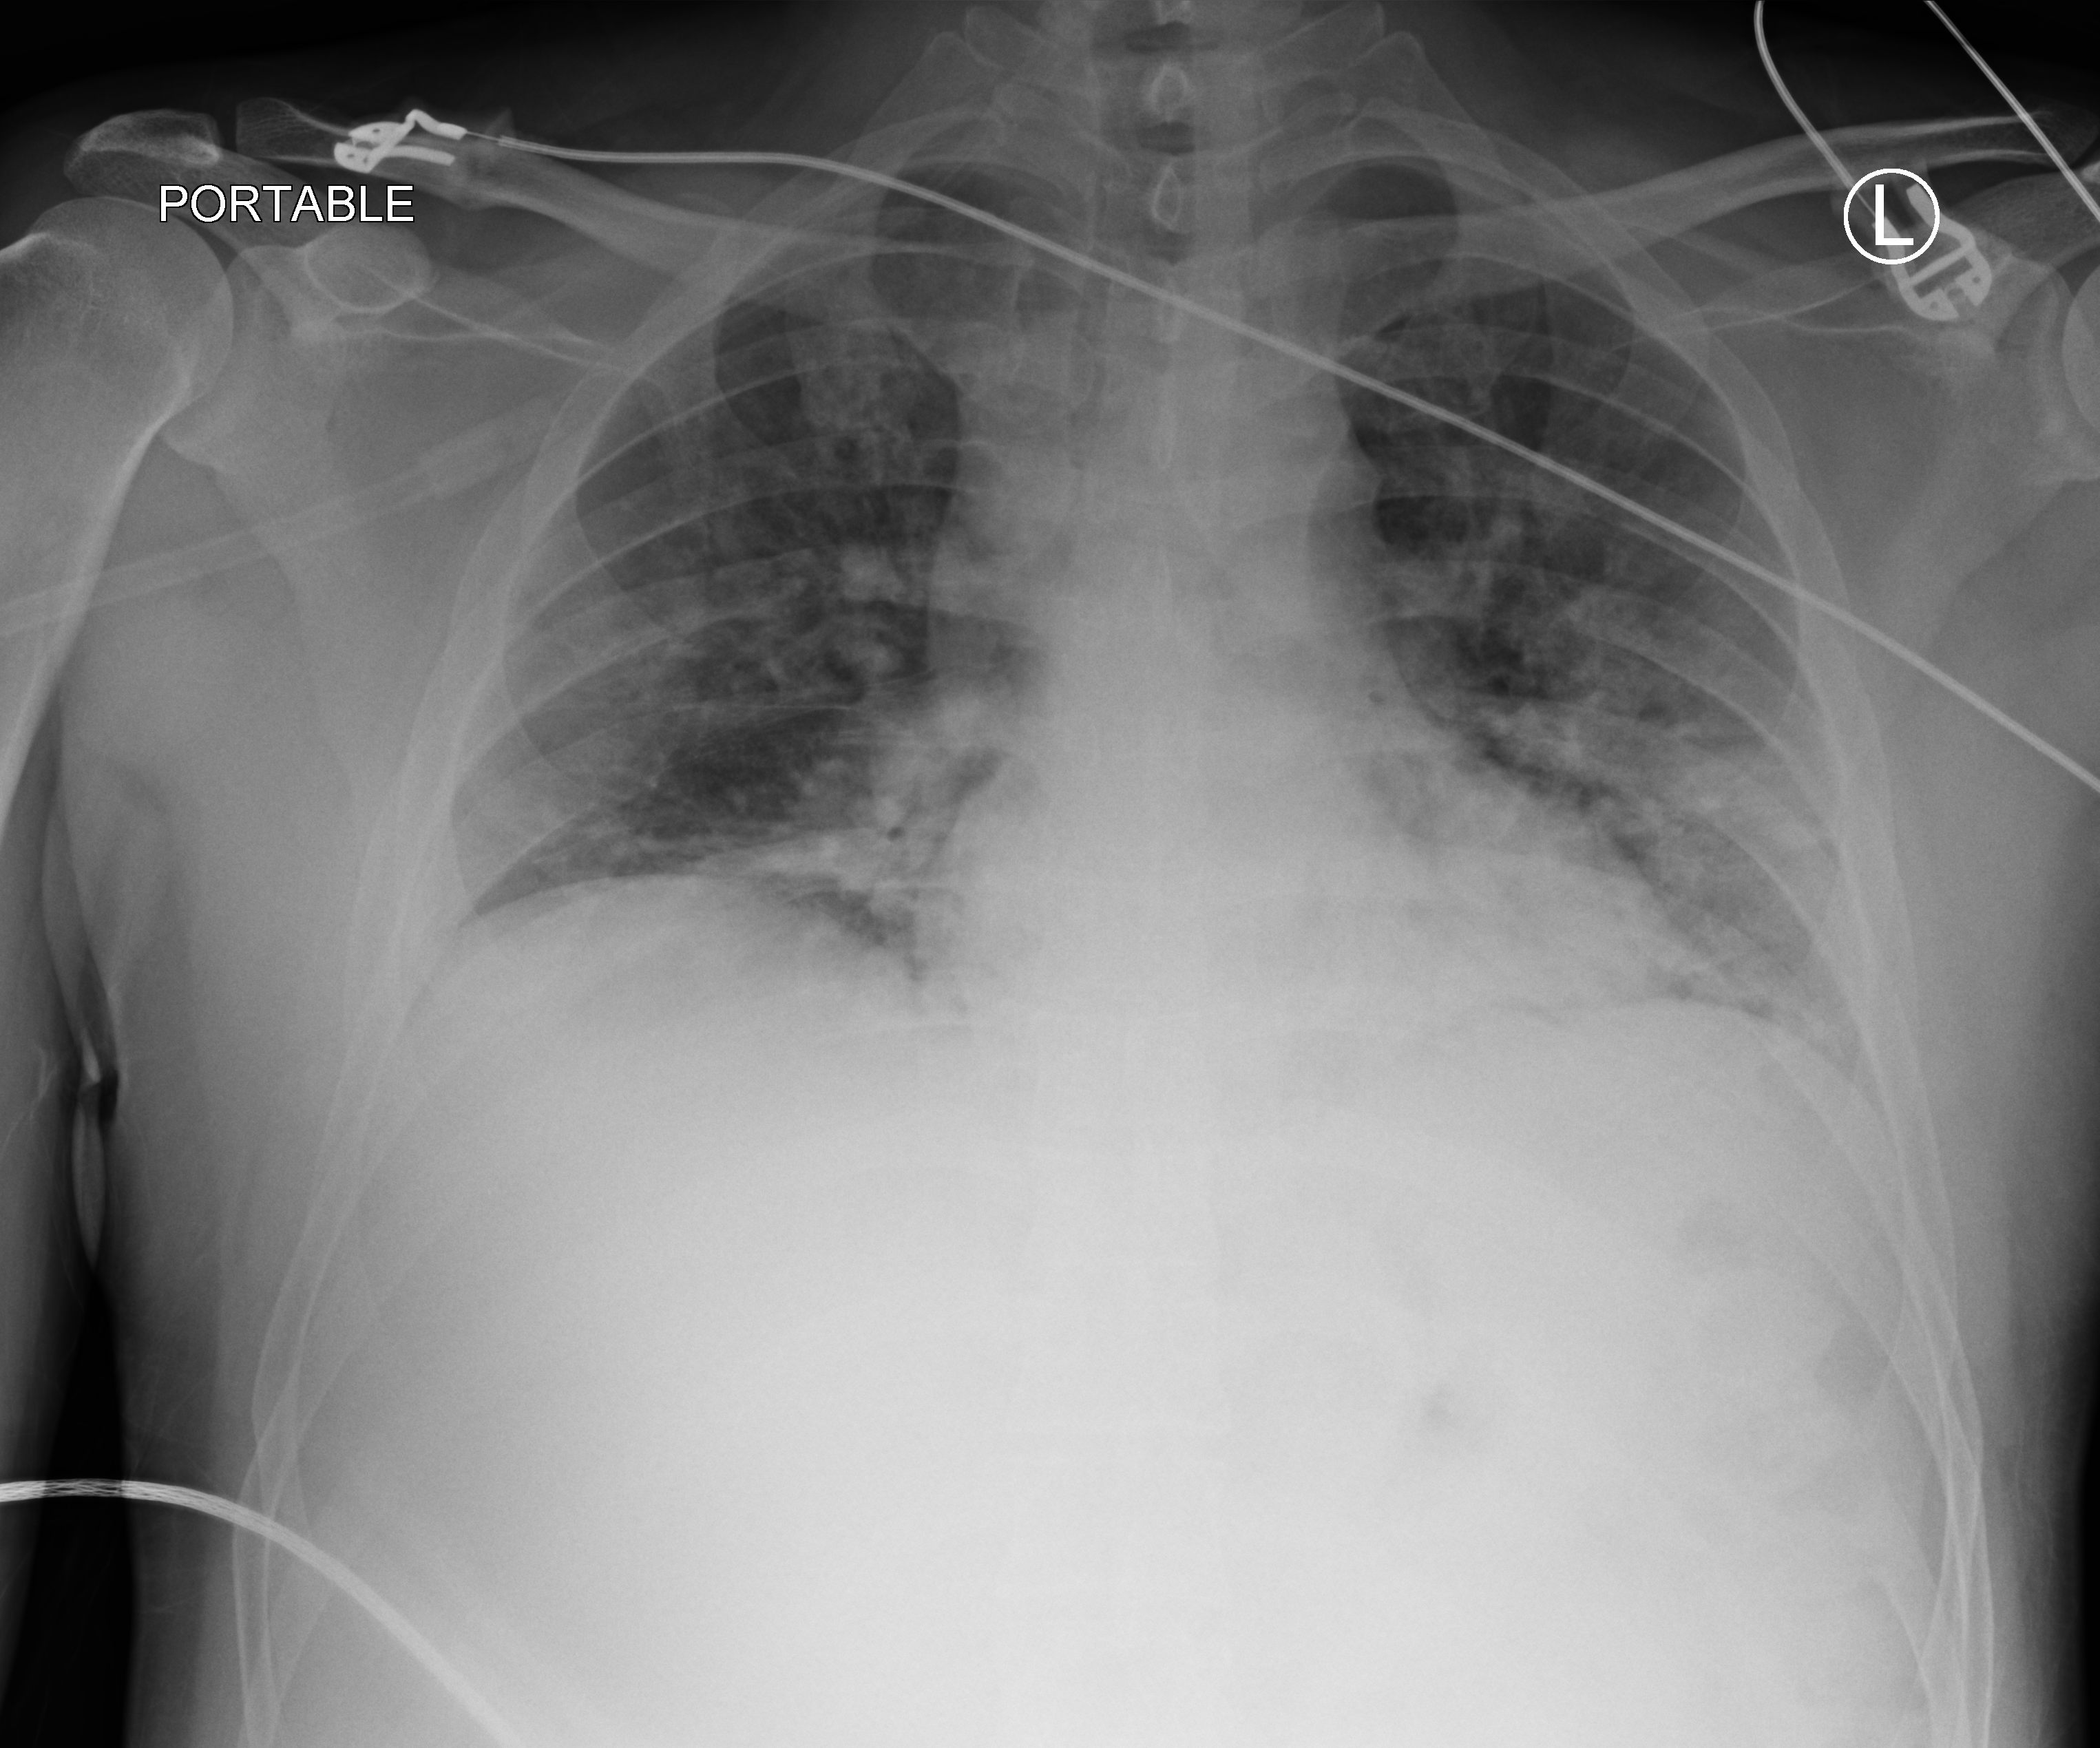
Chest X-ray, frontal view.
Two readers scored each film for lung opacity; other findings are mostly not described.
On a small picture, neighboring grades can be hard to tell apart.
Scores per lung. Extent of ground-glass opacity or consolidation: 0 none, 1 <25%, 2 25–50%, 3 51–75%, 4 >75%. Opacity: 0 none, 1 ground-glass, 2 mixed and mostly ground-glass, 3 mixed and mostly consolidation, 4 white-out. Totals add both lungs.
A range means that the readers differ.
Right lung extent 3, opacity 2; left lung extent 3, opacity 3. Mean totals: extent 6 of 8, opacity 5 of 8.